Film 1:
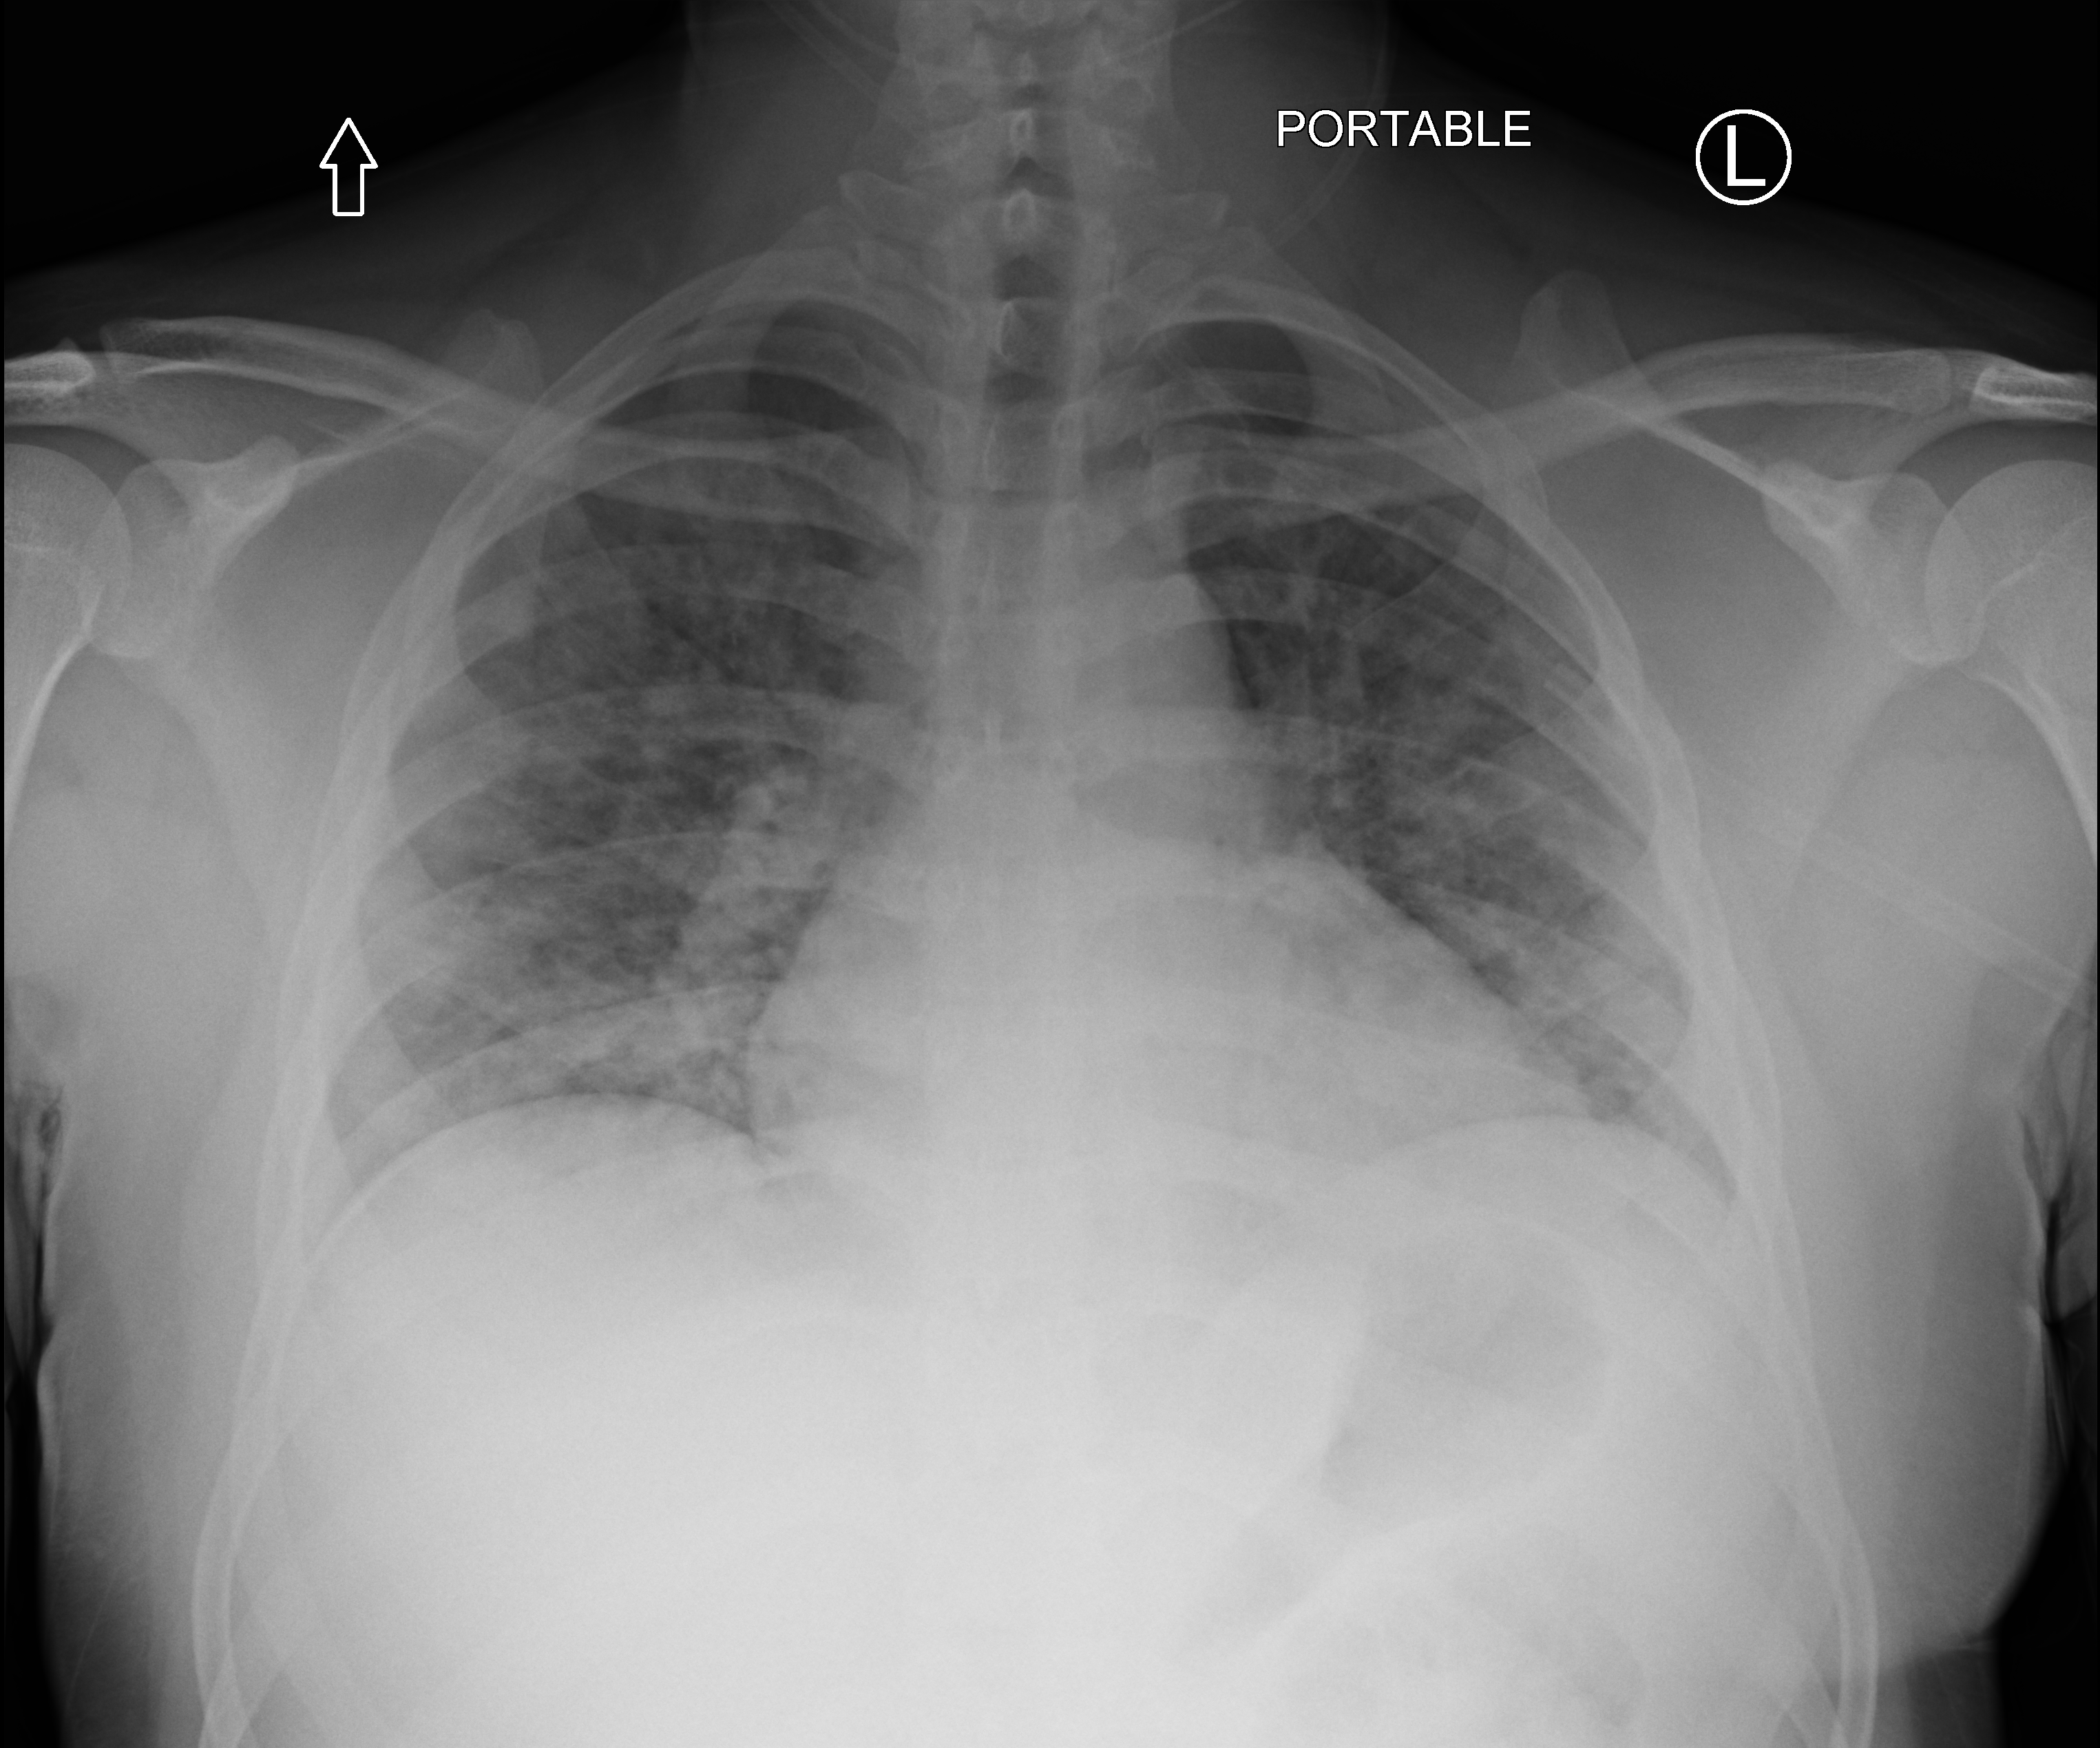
Chest X-ray, frontal view.
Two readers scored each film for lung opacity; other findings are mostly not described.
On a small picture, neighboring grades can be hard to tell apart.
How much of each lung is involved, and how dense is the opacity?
Right lung: mixed opacity, mostly ground-glass, involving 51–100% (readers differ). Left lung: mixed opacity, mostly ground-glass, involving 51–100% (readers differ).
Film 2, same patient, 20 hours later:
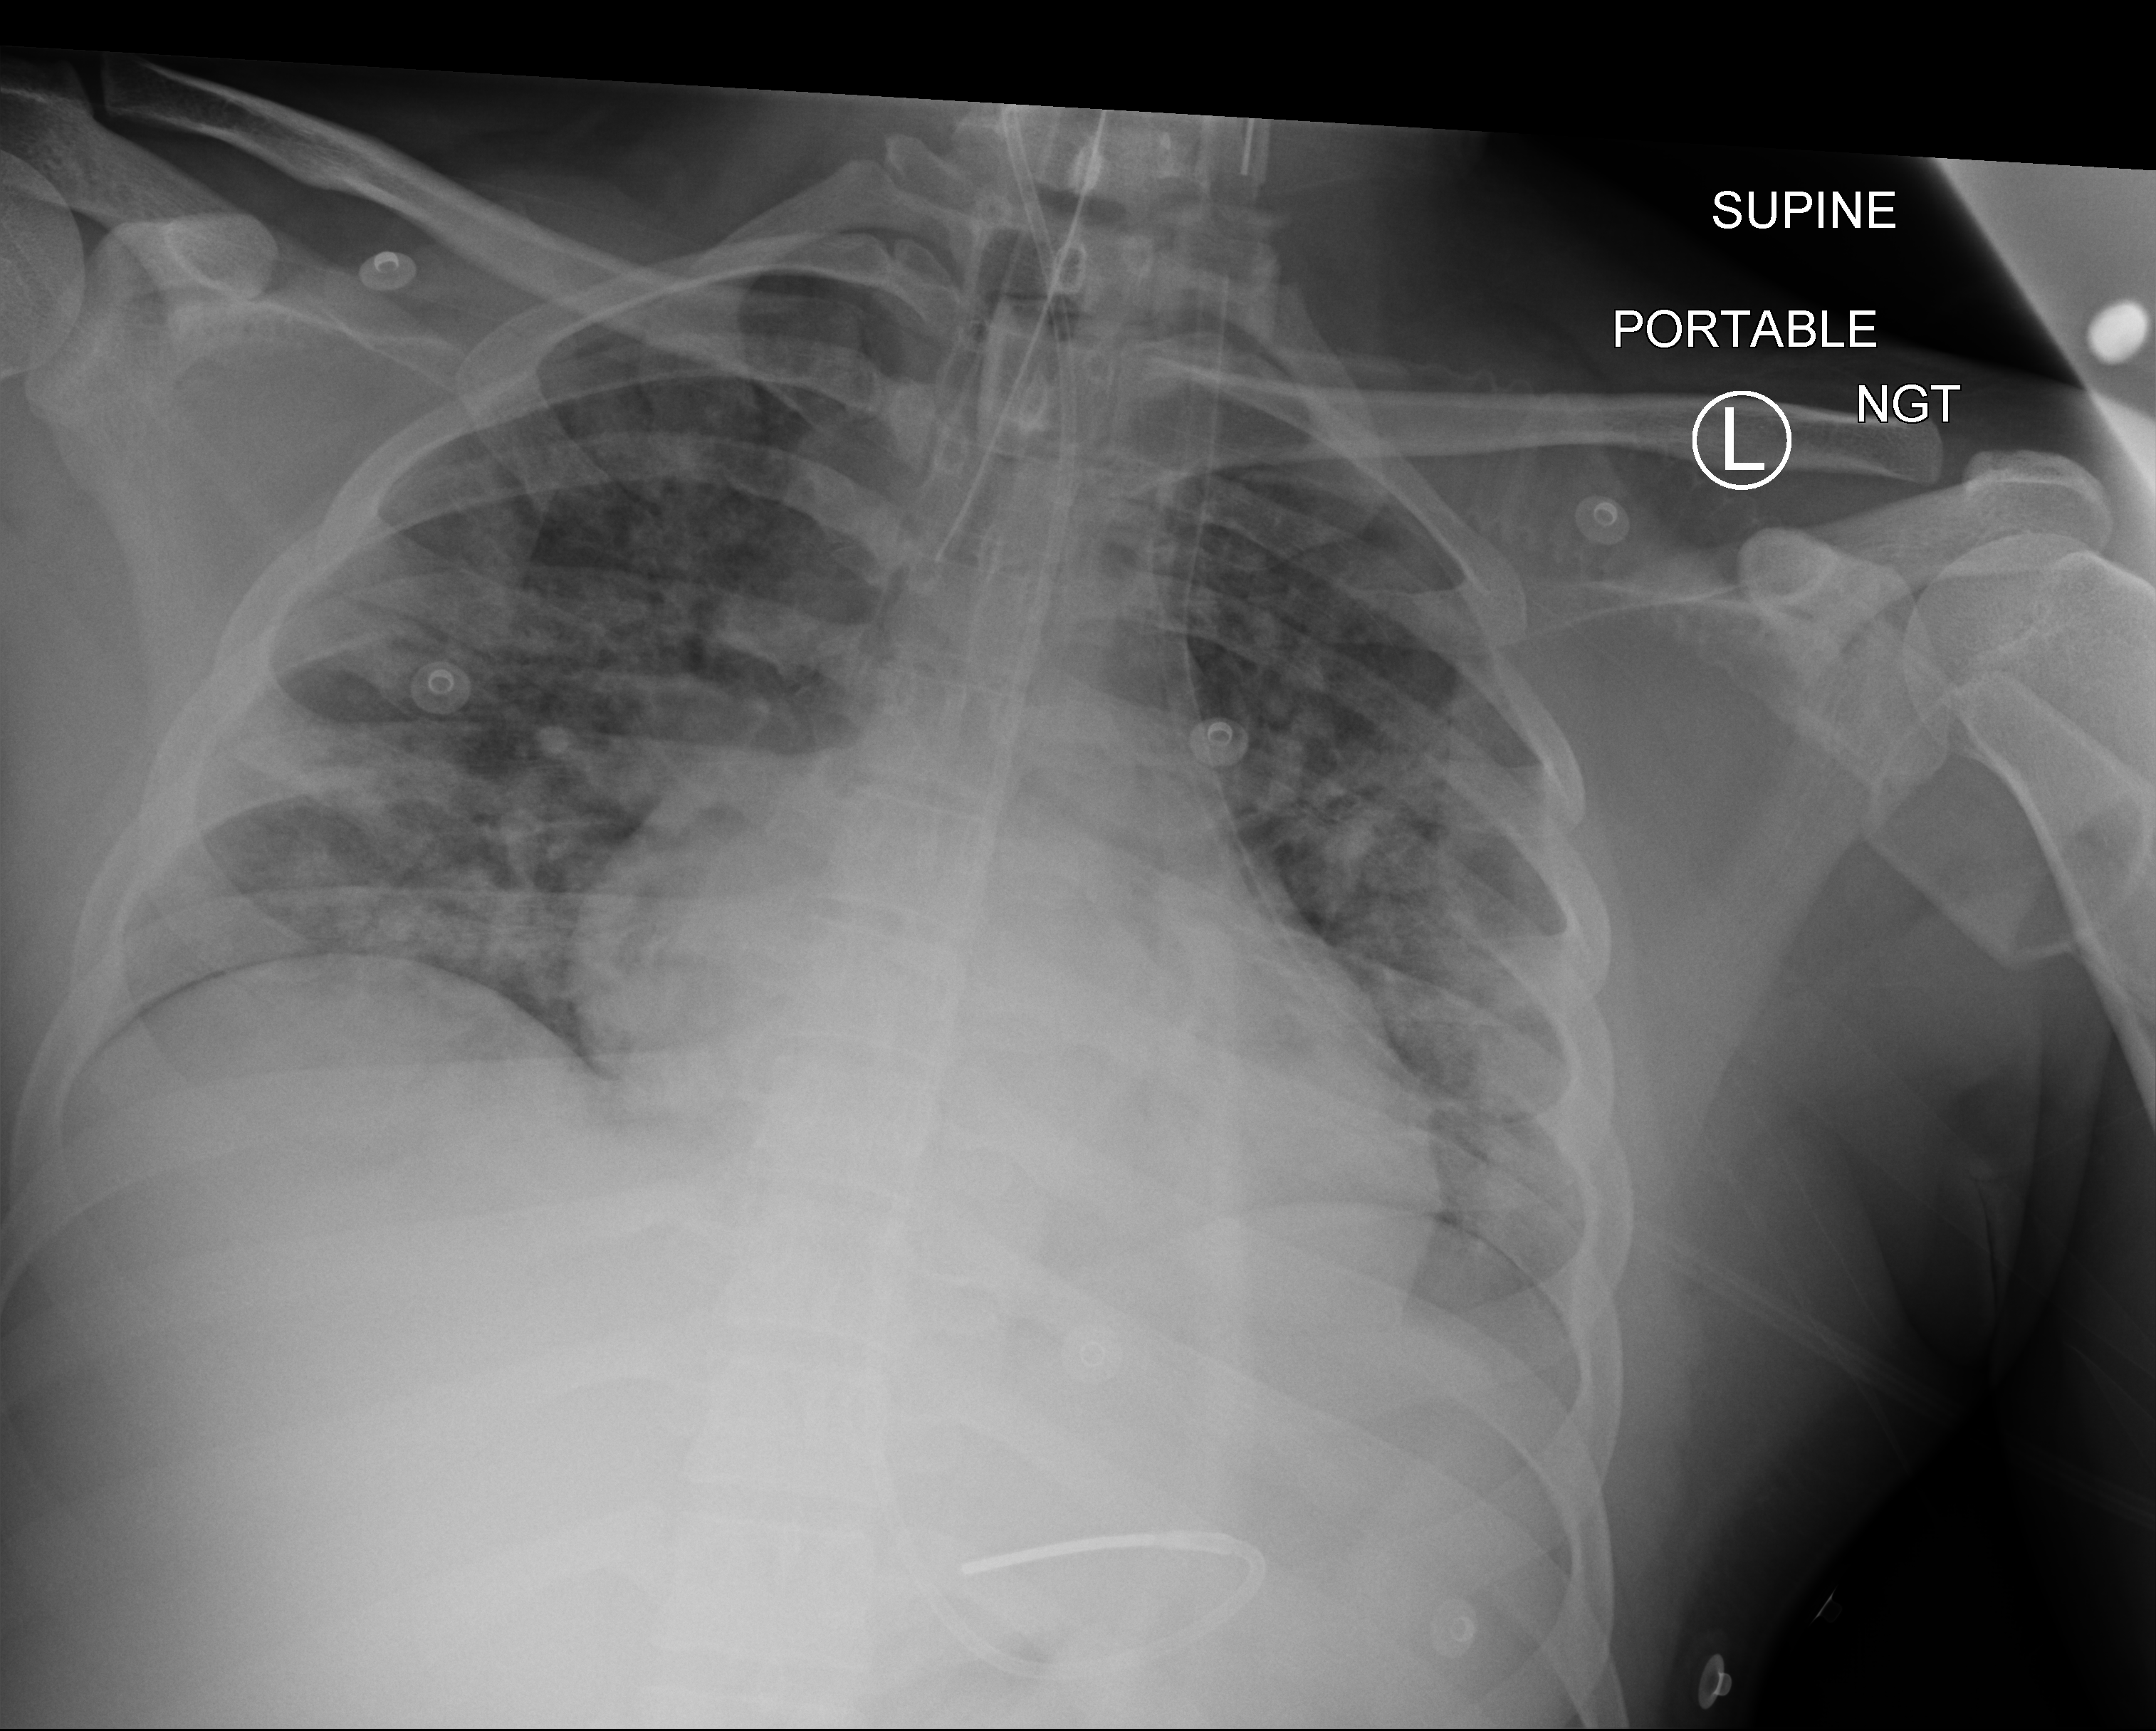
Right lung: mixed opacity, mostly ground-glass, involving 51–100% (readers differ). Left lung: mixed opacity, mostly ground-glass, involving 51–100% (readers differ).
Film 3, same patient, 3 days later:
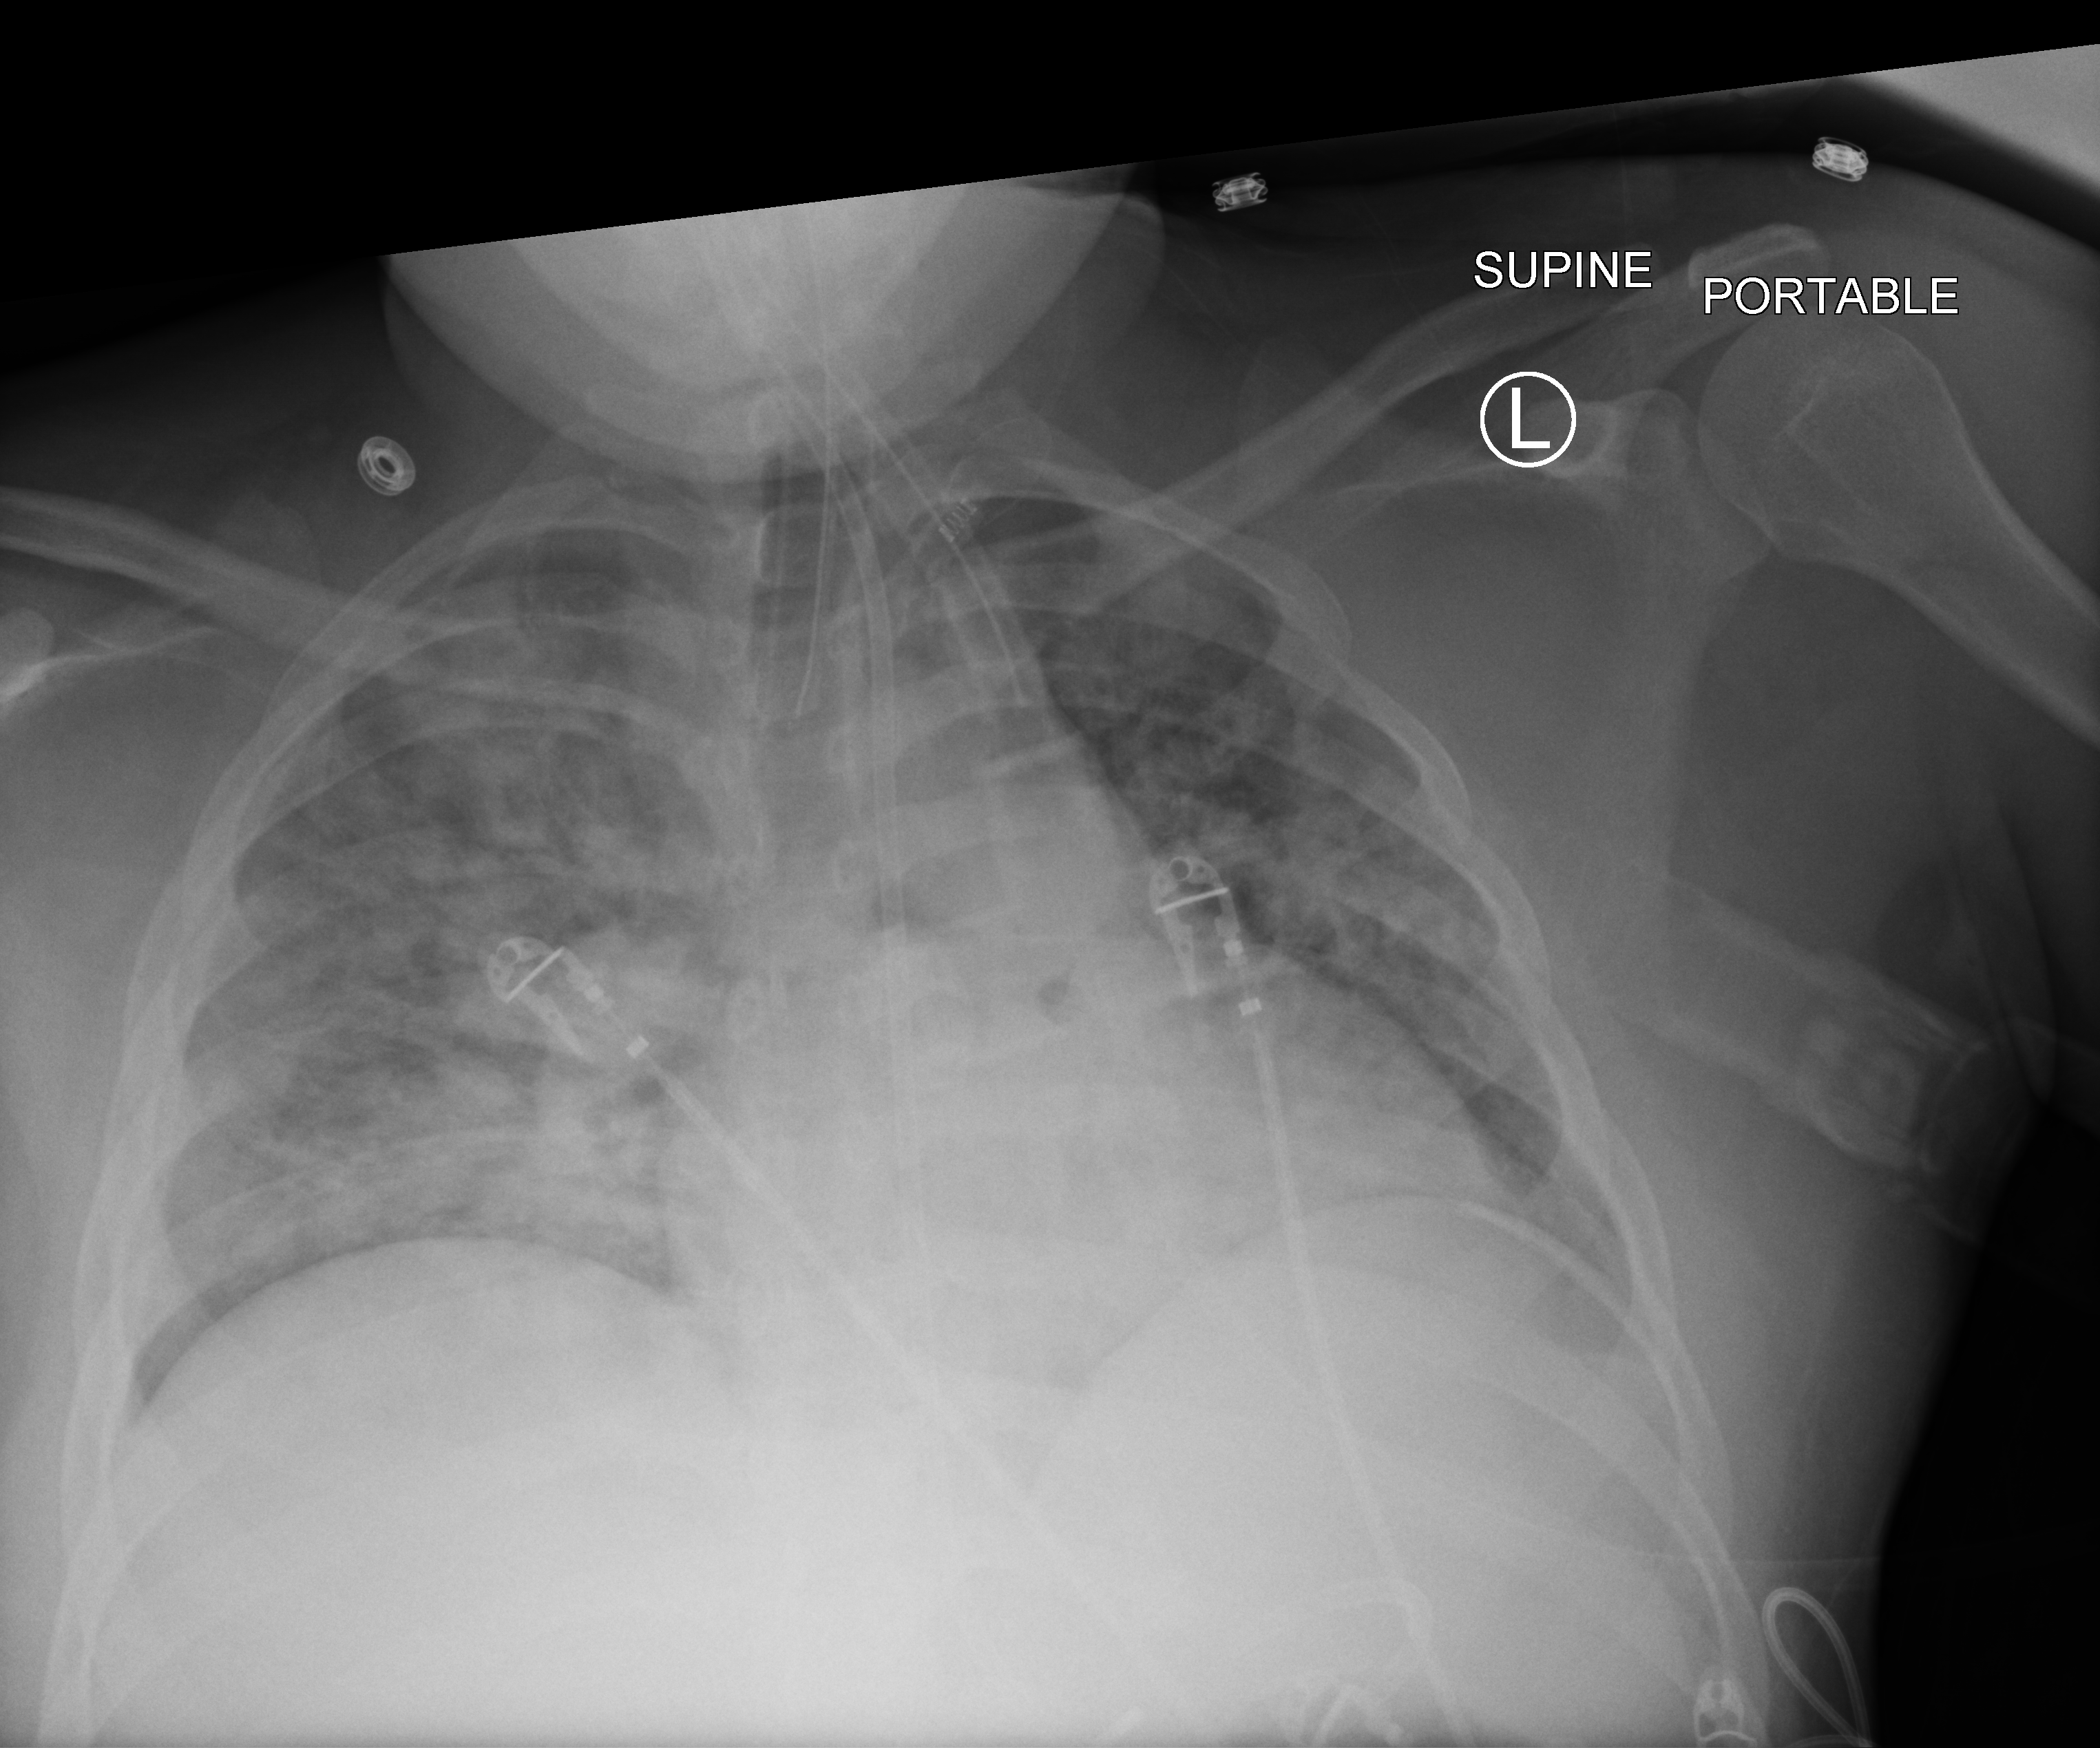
Right lung: mixed opacity, mostly consolidation, involving over 75%. Left lung: mixed opacity, mostly ground-glass, involving 51–100% (readers differ).
Mean total extent rose from 7 of 8 on the first film to 7.5 on the last.